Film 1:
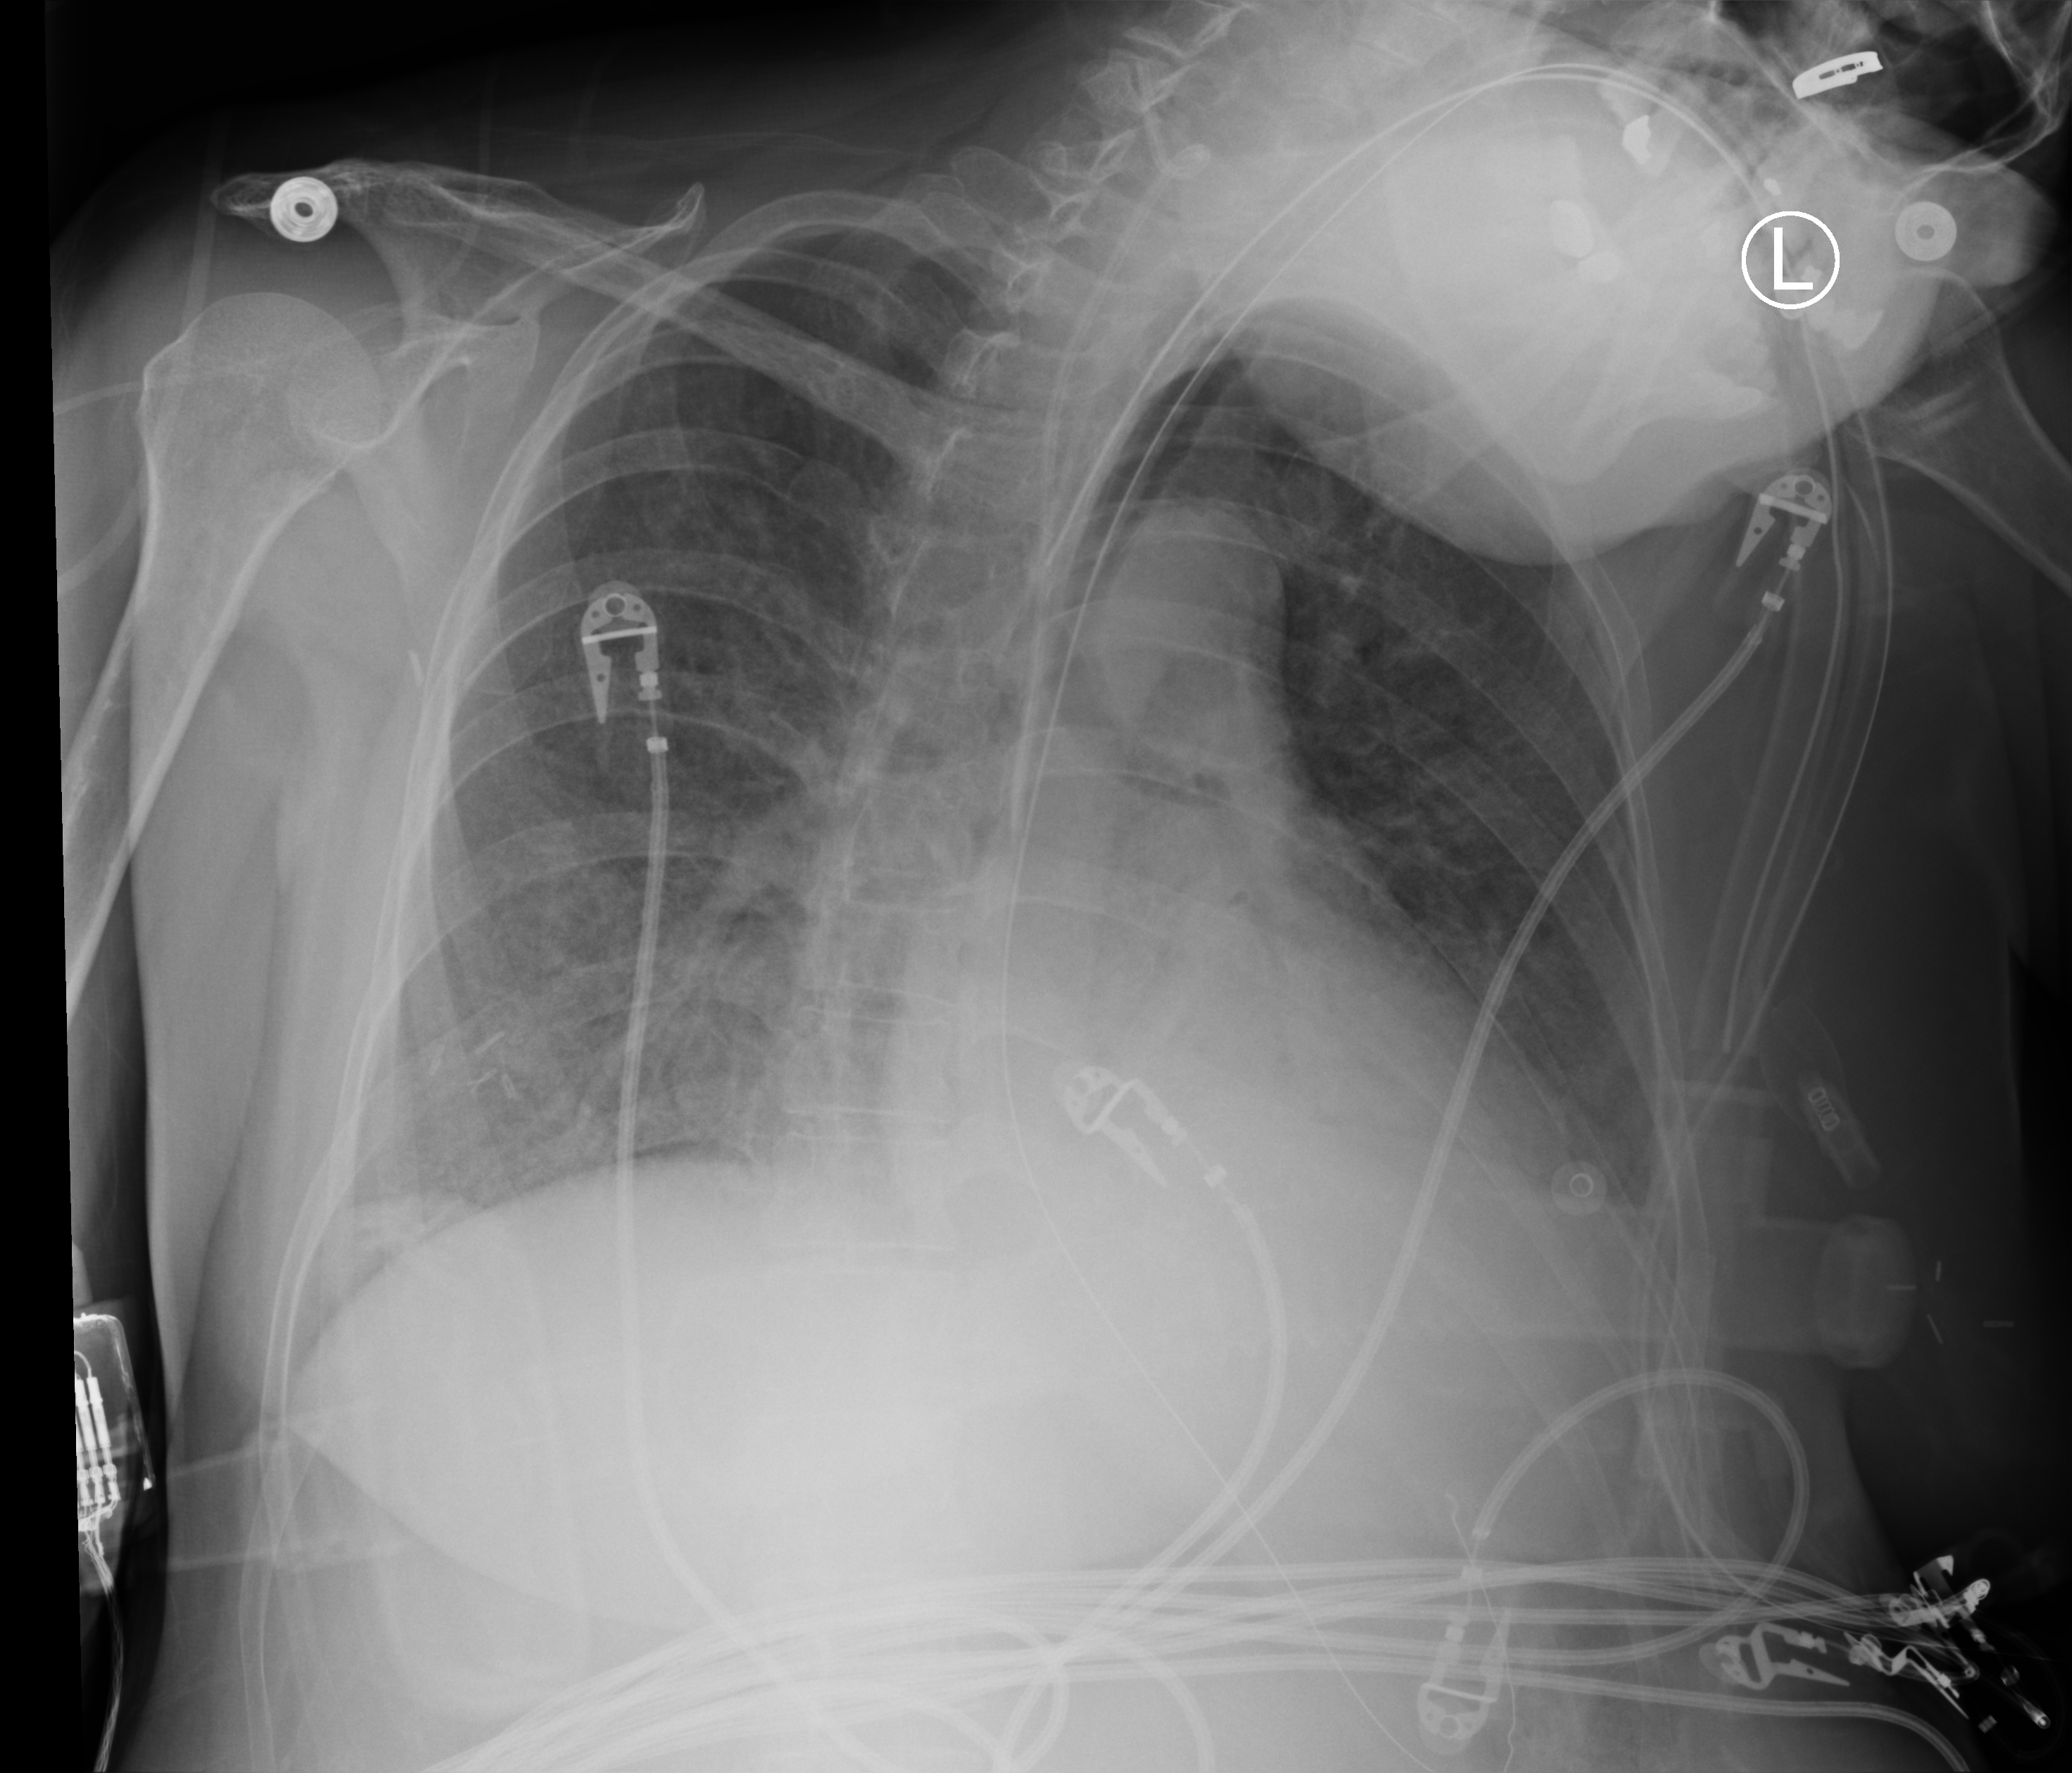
Frontal chest film.
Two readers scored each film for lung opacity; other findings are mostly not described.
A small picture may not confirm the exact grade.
Right lung: ground-glass opacity, involving 25–75% (readers differ). Left lung: ground-glass opacity, involving 25–50%.
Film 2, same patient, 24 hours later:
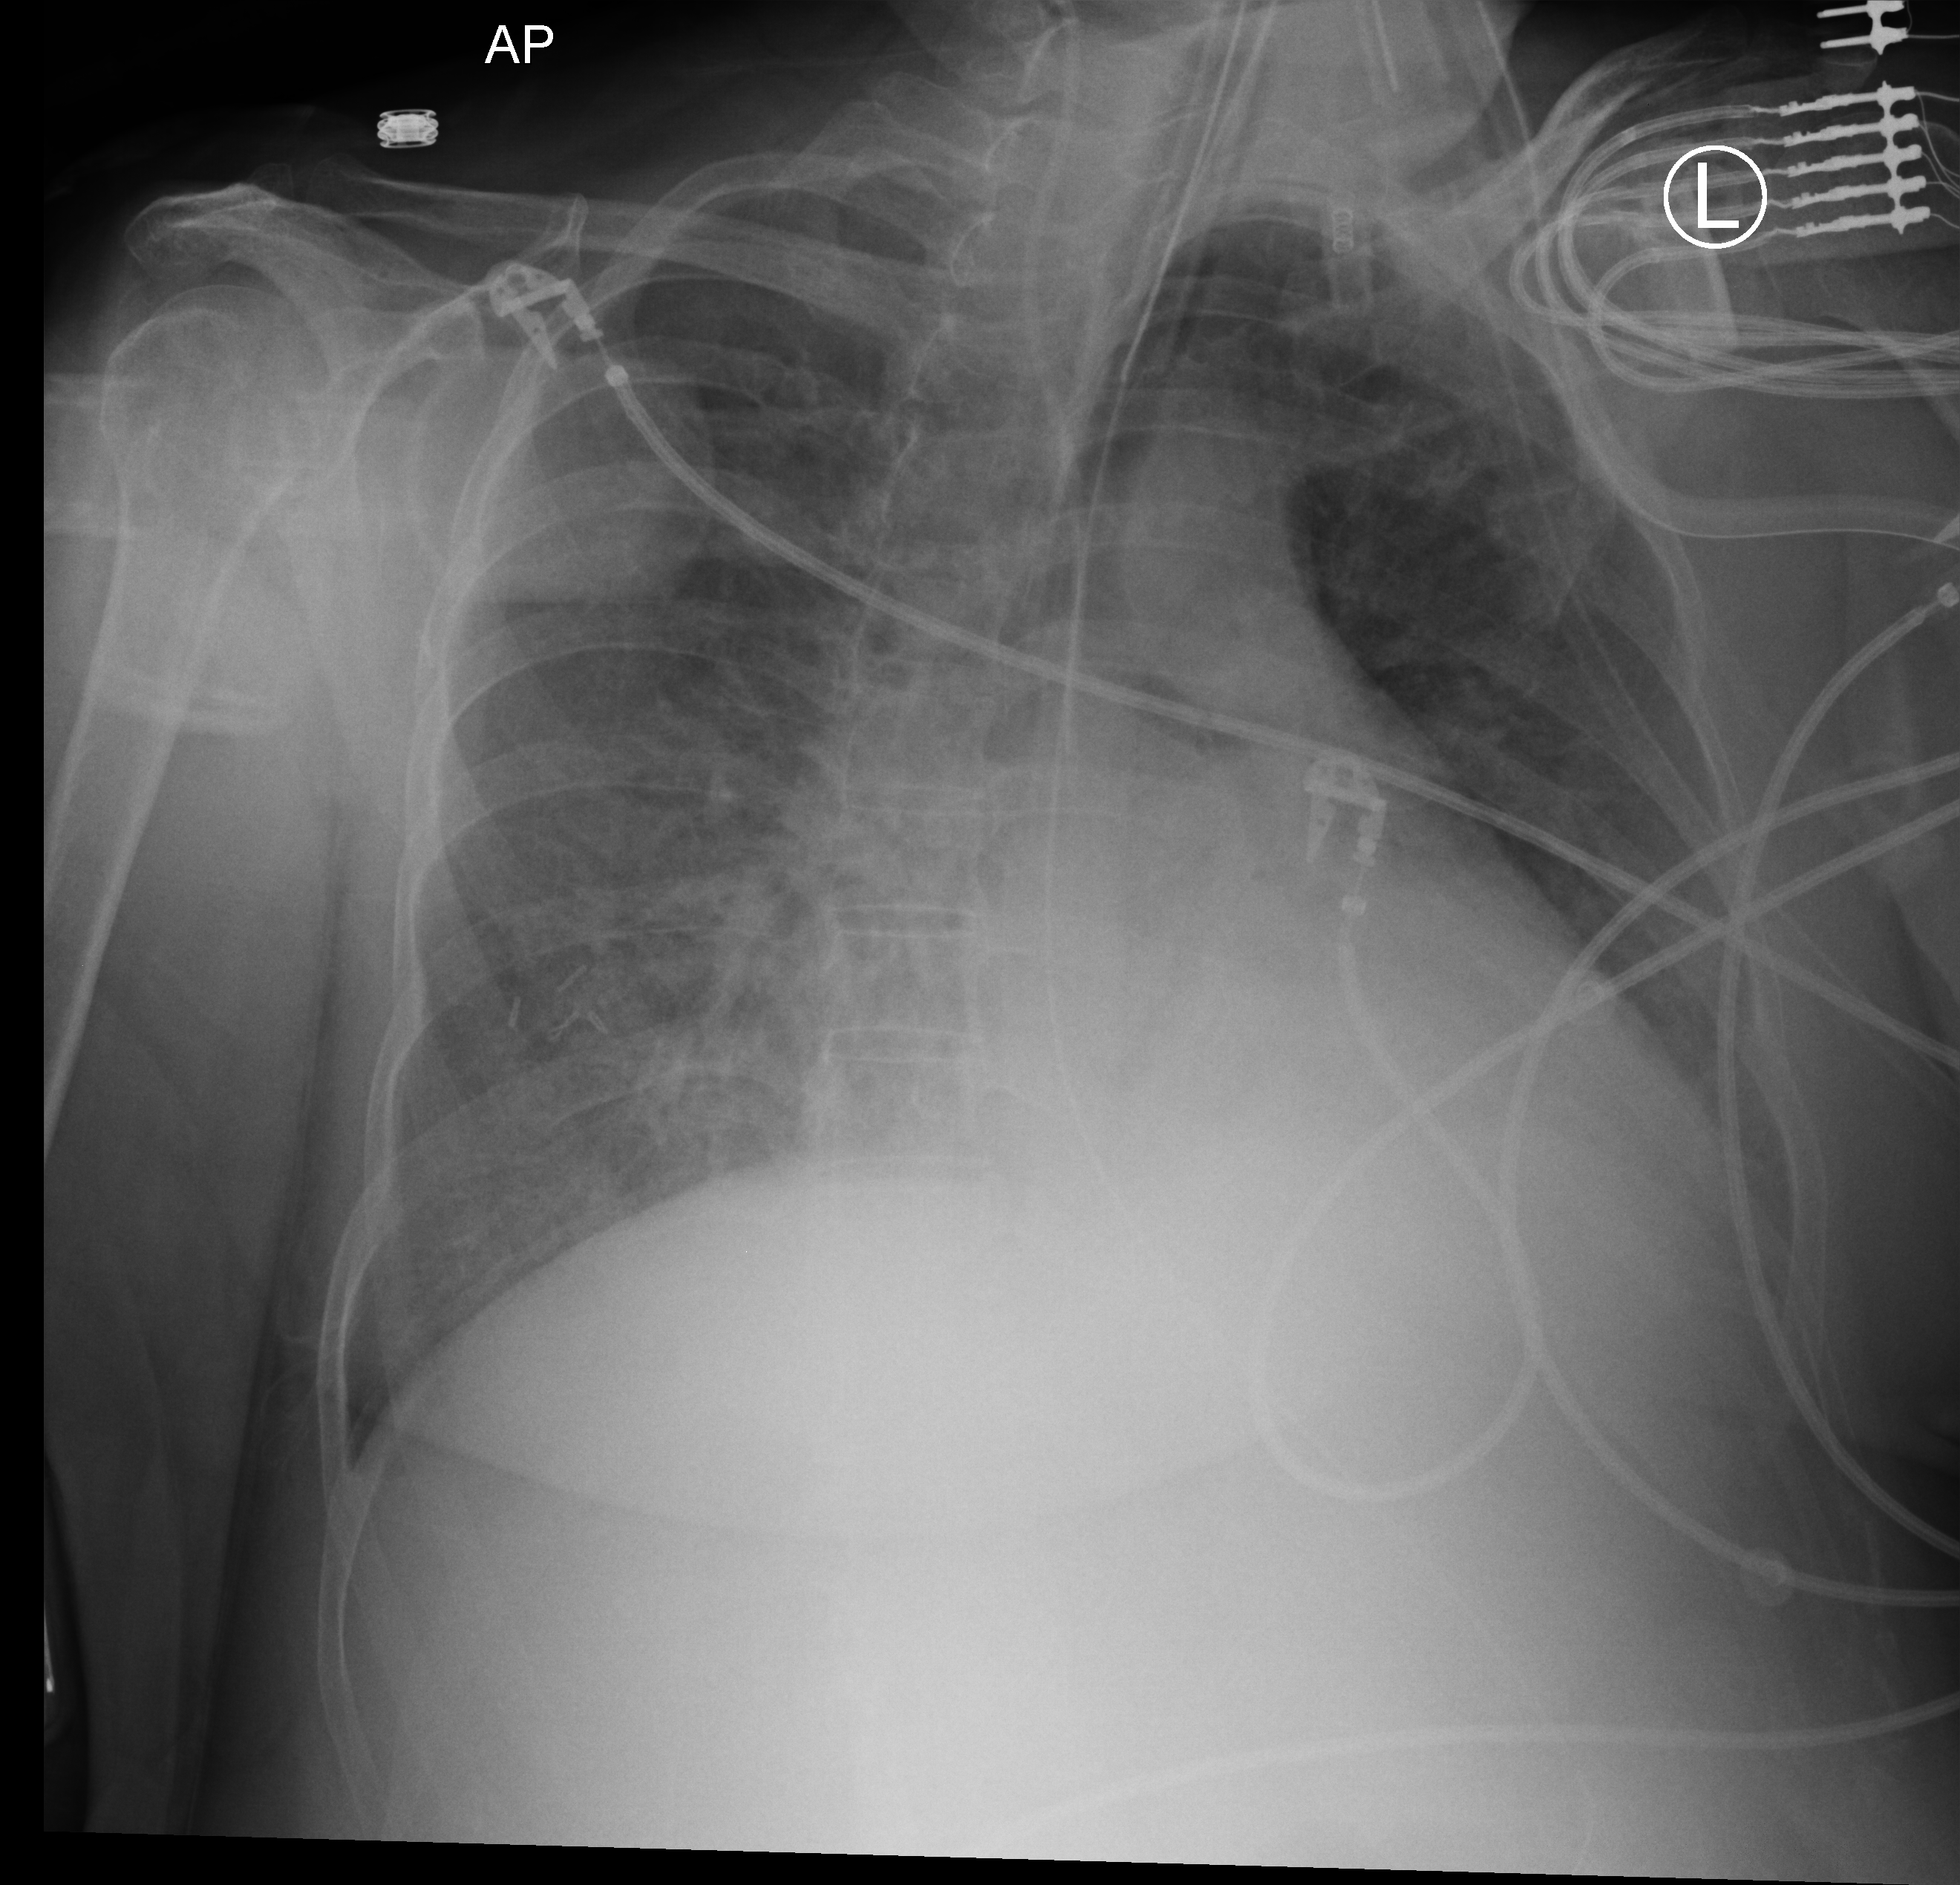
Right lung: ground-glass opacity, involving 25–75% (readers differ). Left lung: ground-glass opacity, involving 25–50%.
The first and last films have the same mean total extent, 4.5 of 8.